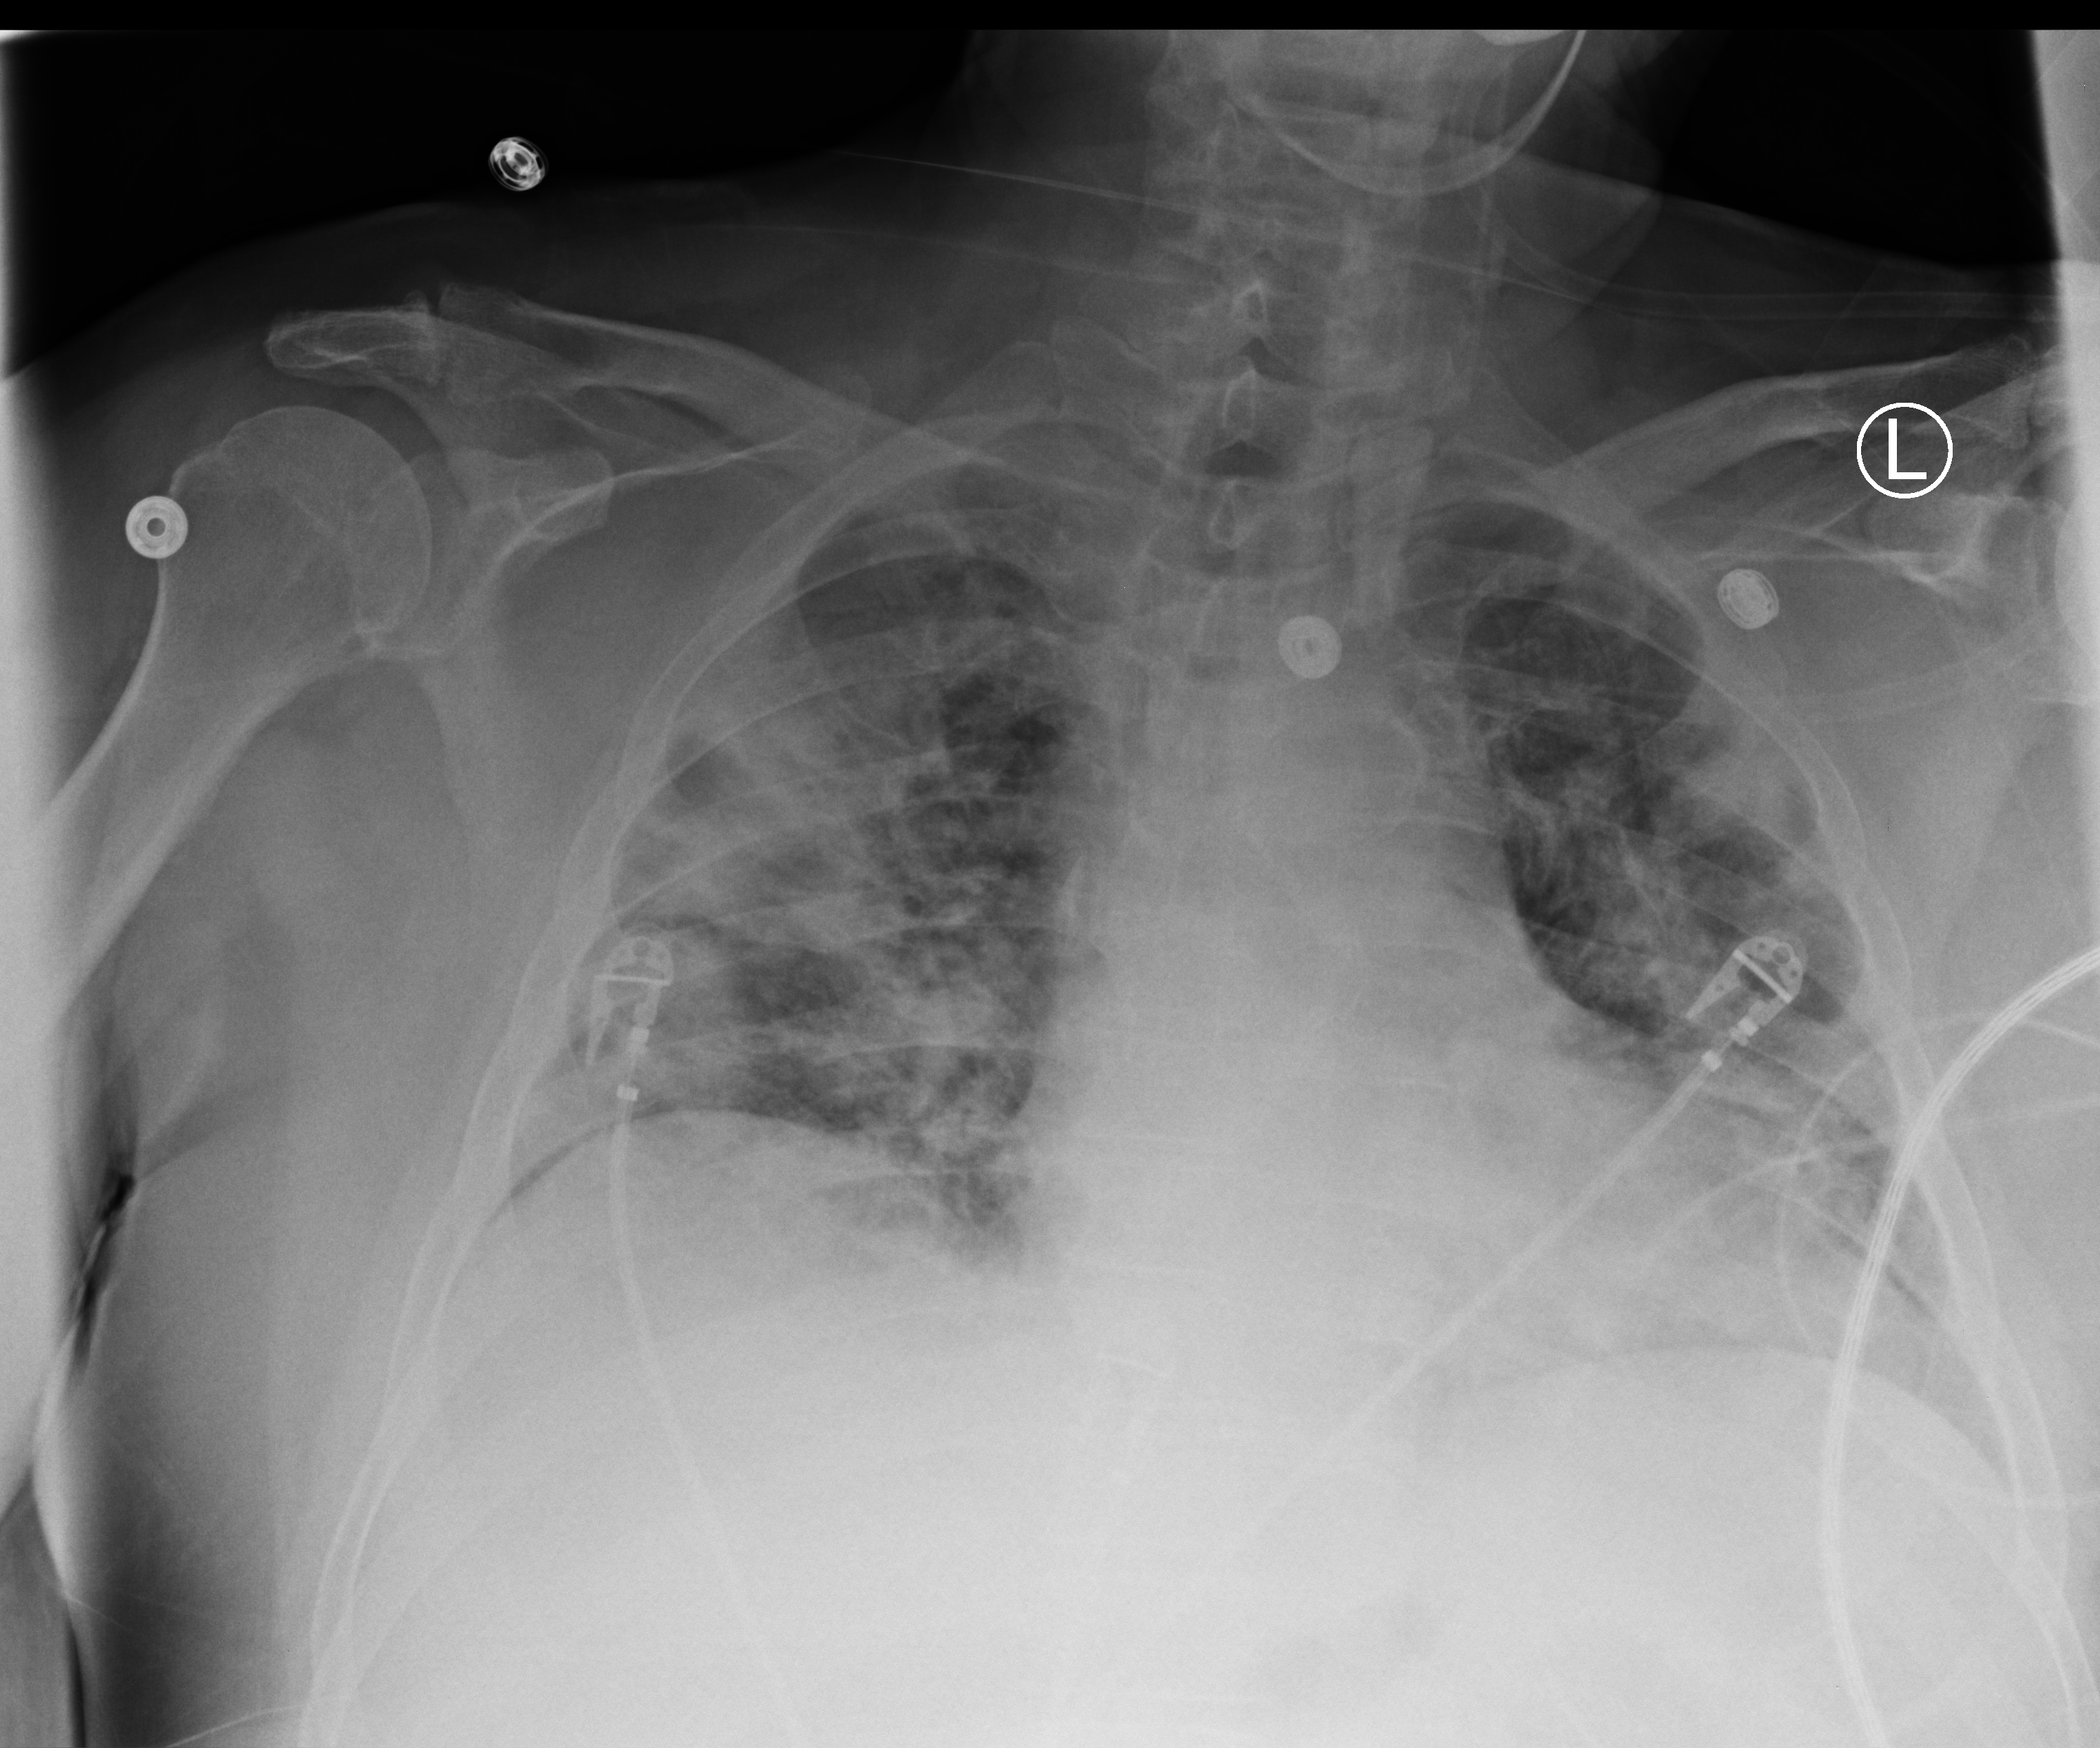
Frontal chest film.
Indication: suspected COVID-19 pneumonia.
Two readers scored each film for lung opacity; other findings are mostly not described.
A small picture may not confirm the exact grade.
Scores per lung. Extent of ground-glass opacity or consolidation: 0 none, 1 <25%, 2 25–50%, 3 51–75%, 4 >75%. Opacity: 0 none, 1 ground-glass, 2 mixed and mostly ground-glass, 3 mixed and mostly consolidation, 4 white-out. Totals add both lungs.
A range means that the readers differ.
Right lung extent 4, opacity 3; left lung extent 4, opacity 2–3. Mean totals: extent 8 of 8, opacity 5.5 of 8.